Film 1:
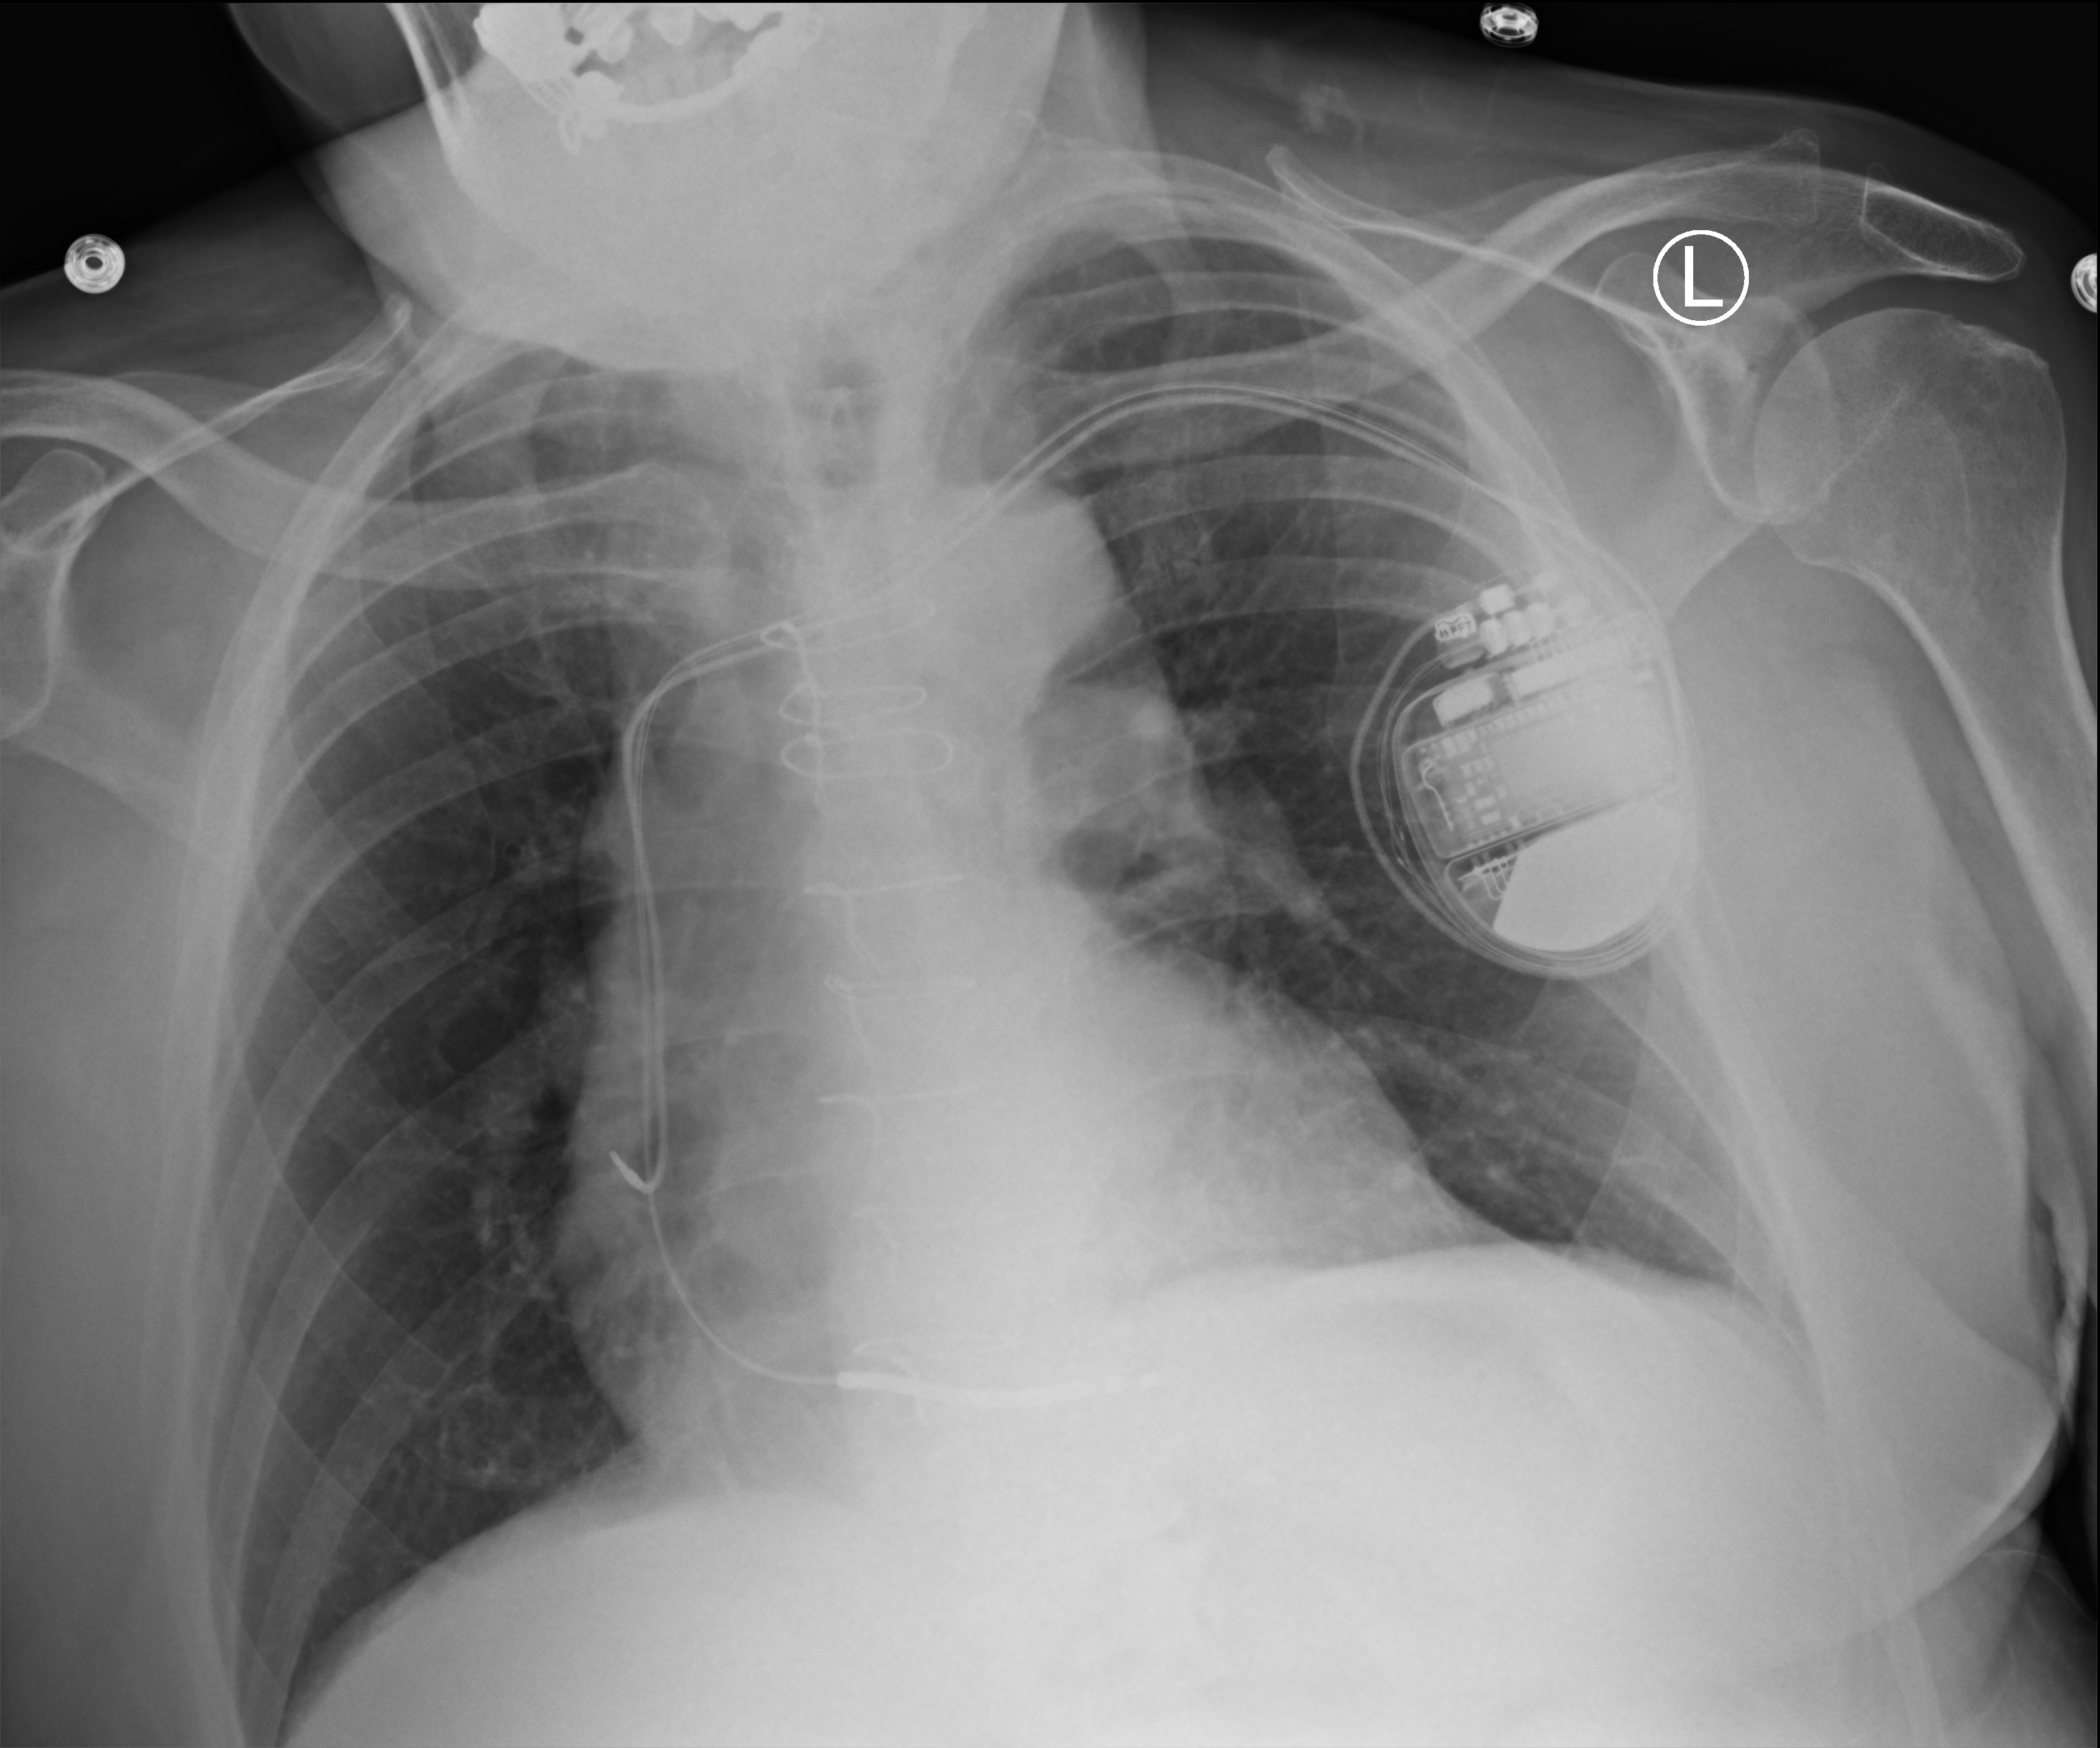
Chest X-ray, frontal view.
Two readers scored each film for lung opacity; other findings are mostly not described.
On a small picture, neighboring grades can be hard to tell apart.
Both lungs are clear of ground-glass opacity and consolidation.
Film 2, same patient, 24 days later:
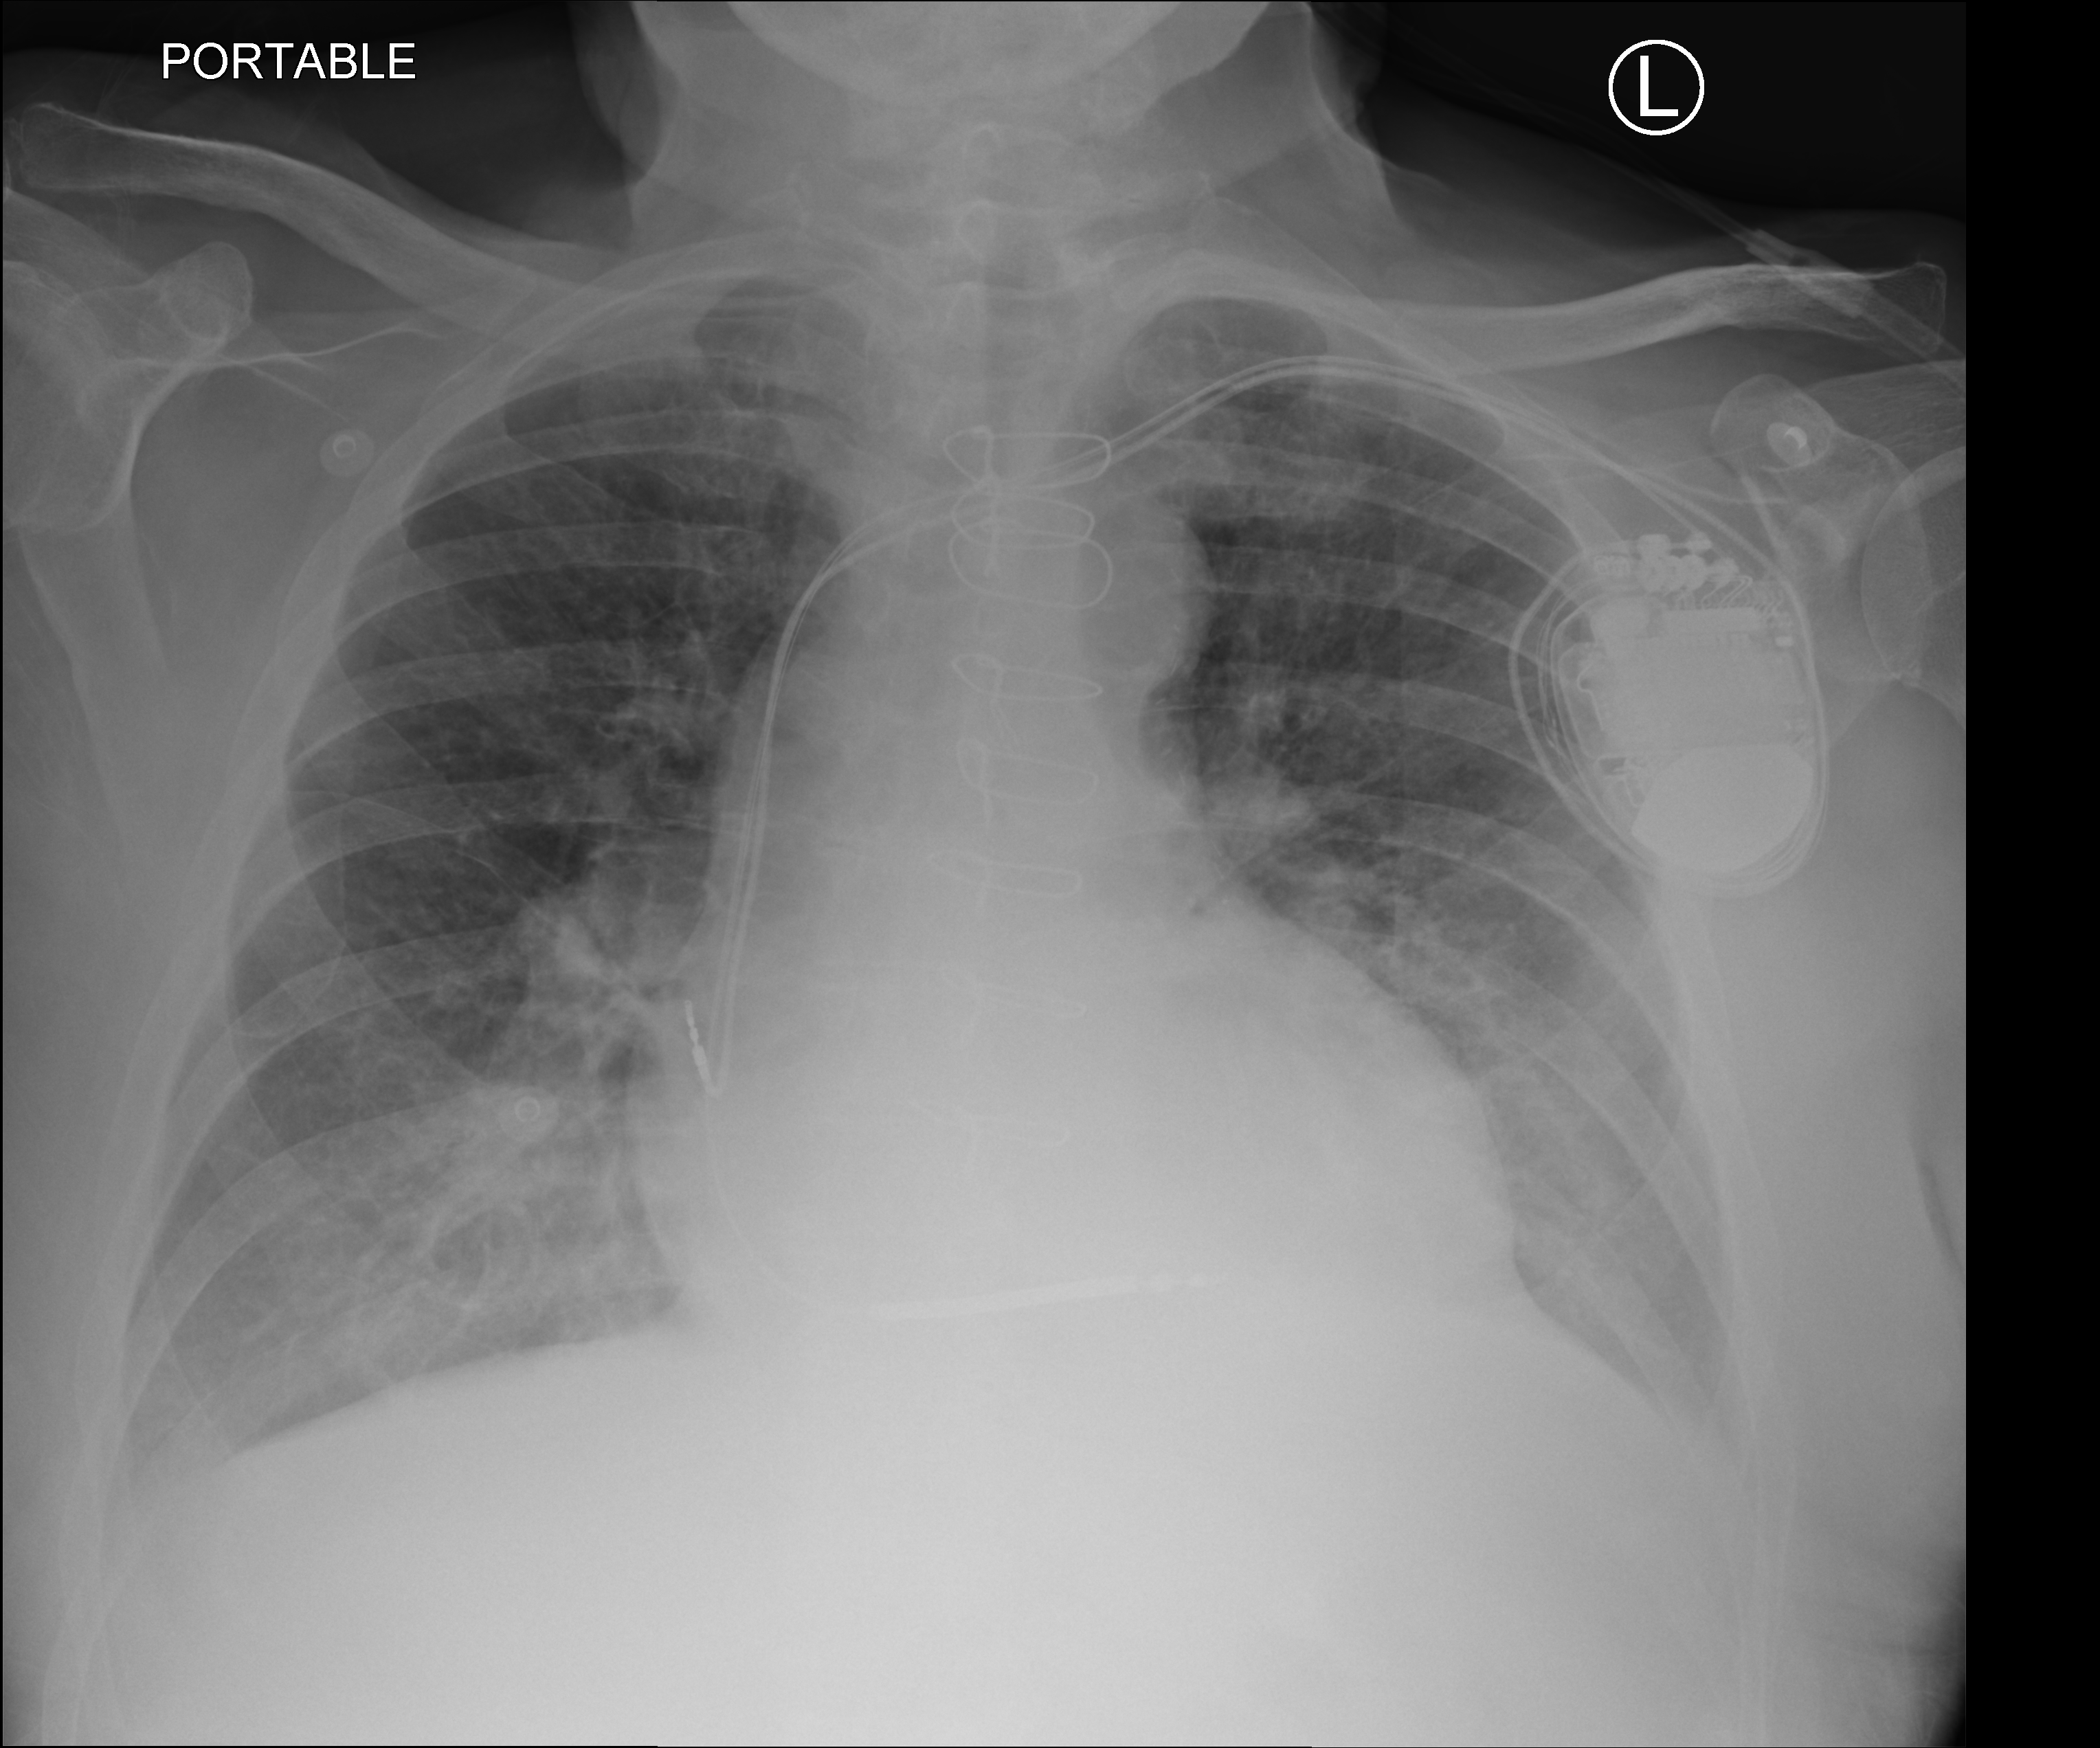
Right lung: ground-glass opacity, involving 25–50%. Left lung: ground-glass opacity, involving 25–75% (readers differ).
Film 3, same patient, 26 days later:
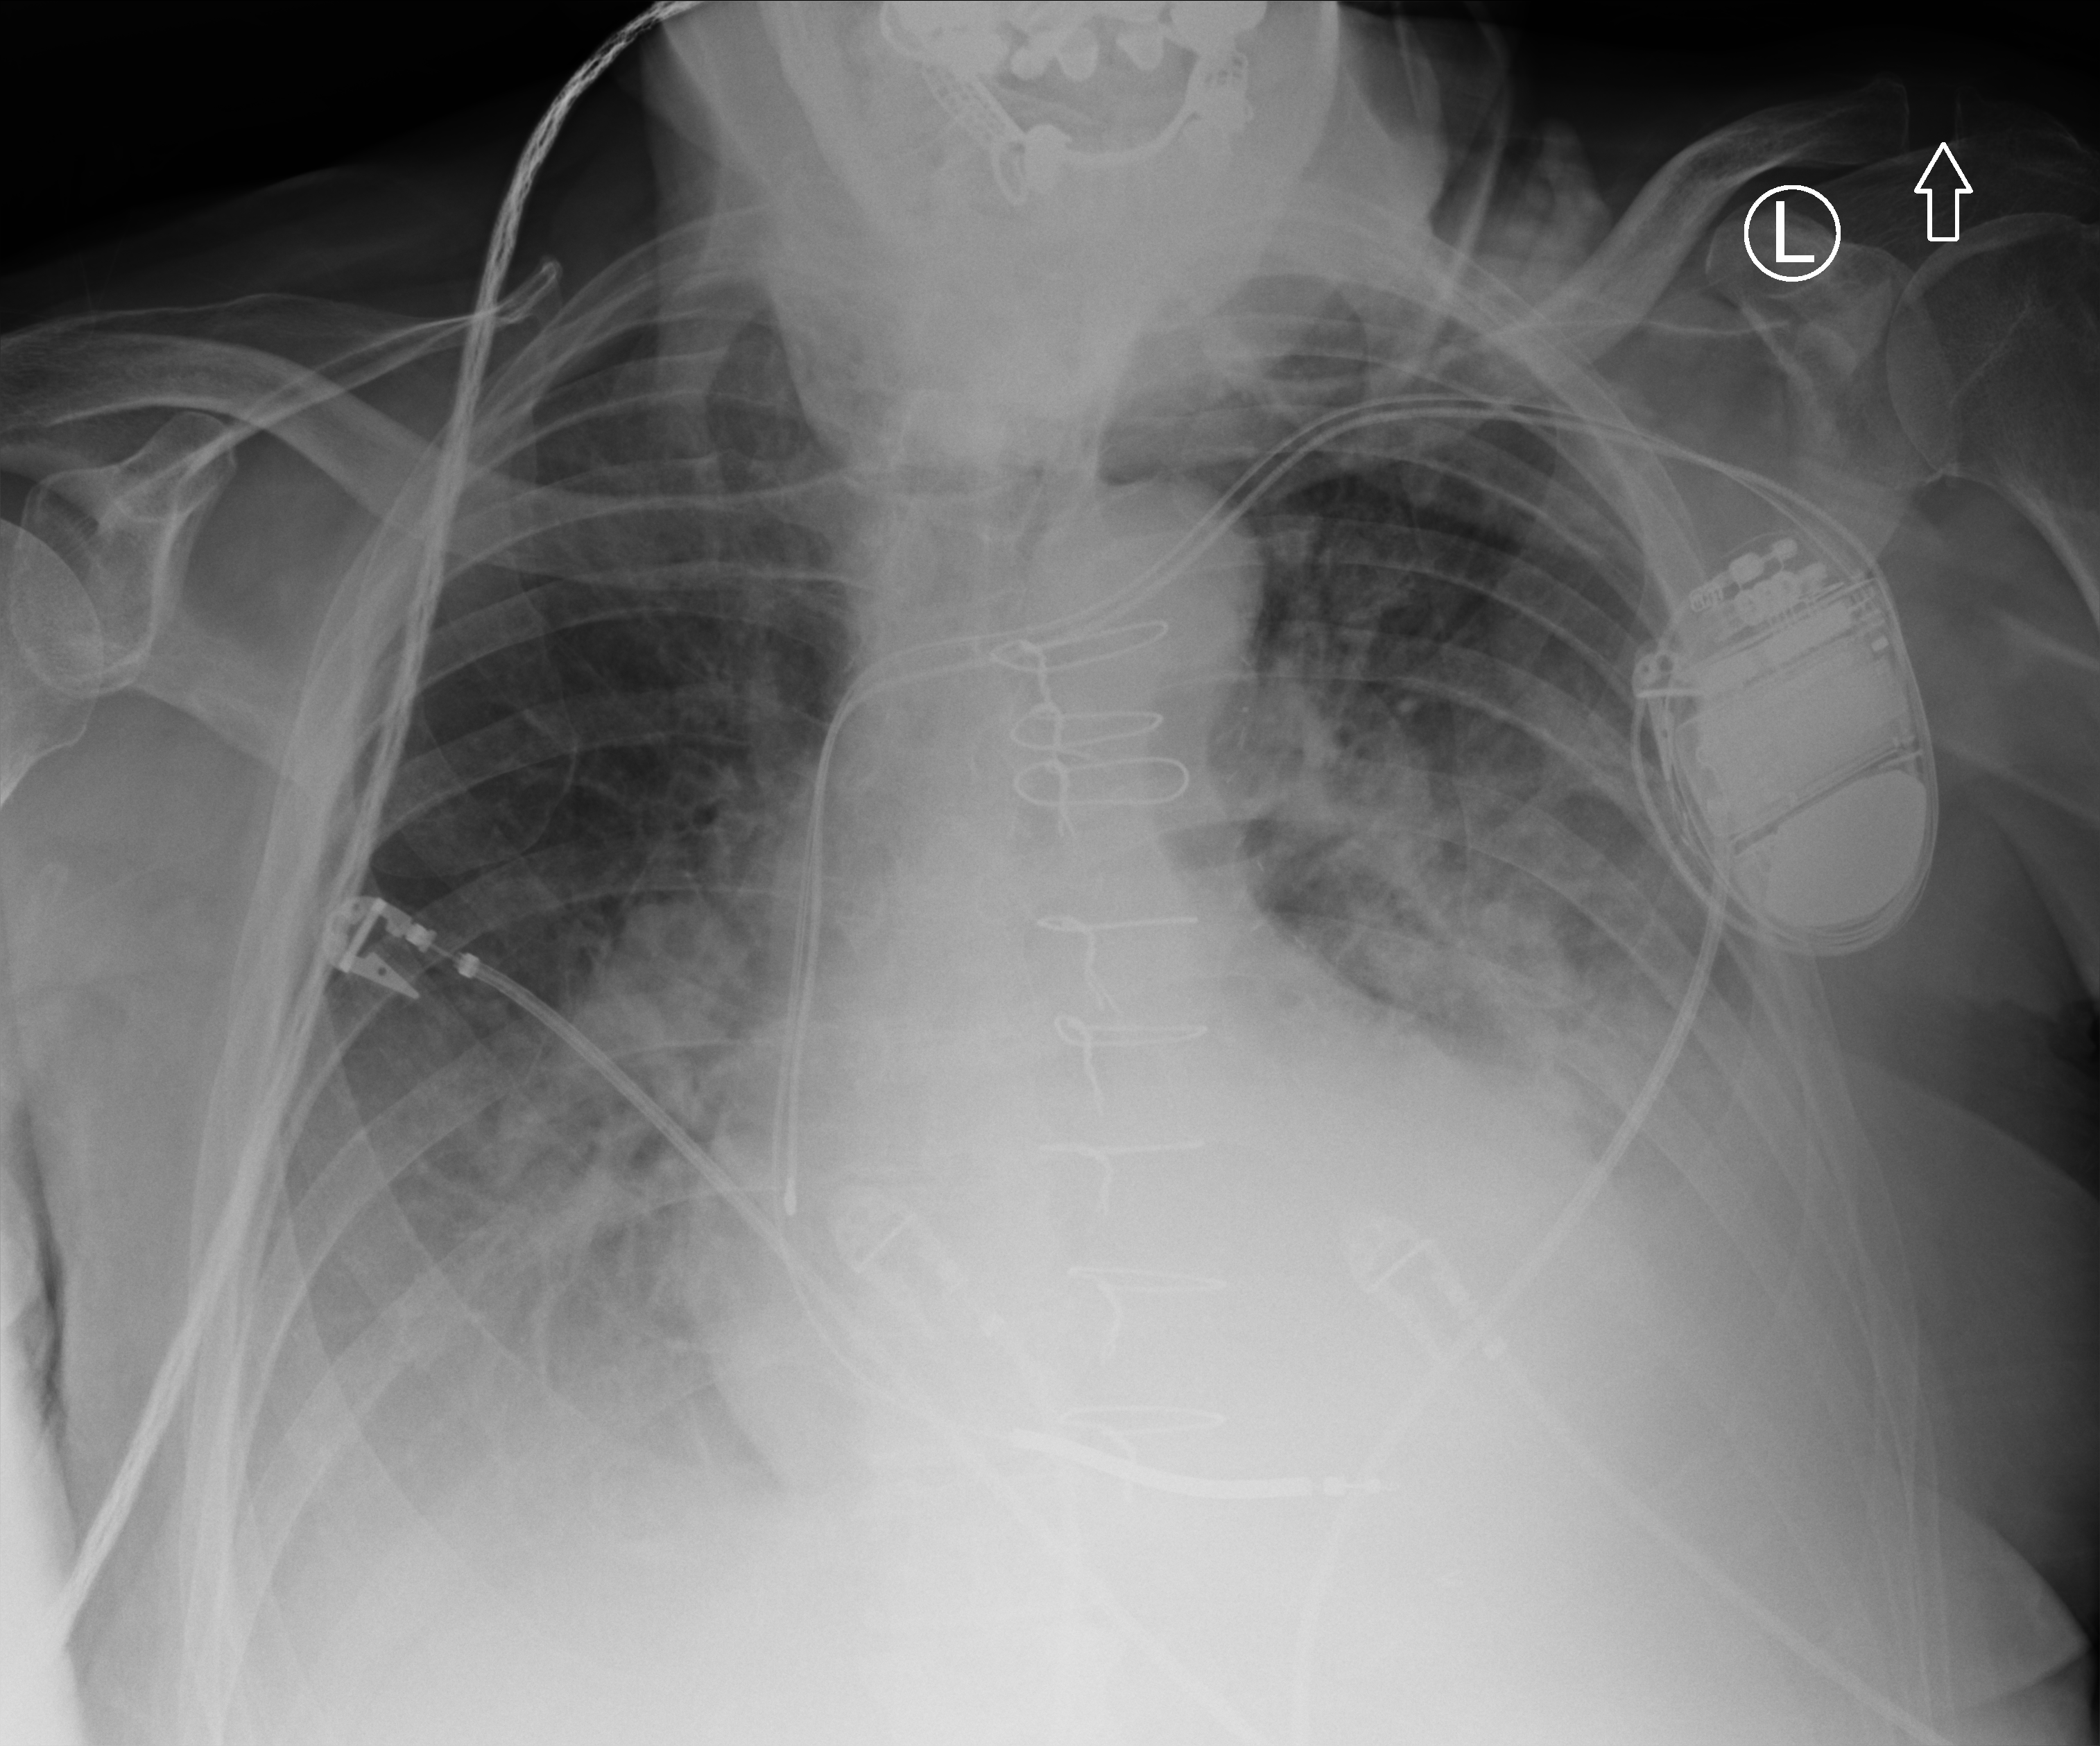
Right lung: one reader saw ground-glass opacity, involving 51–75%; the other saw mixed opacity, mostly ground-glass, involving 25–50%. Left lung: mixed opacity, mostly ground-glass, involving 51–100% (readers differ).
Mean total extent rose from 0 of 8 on the first film to 6 on the last.